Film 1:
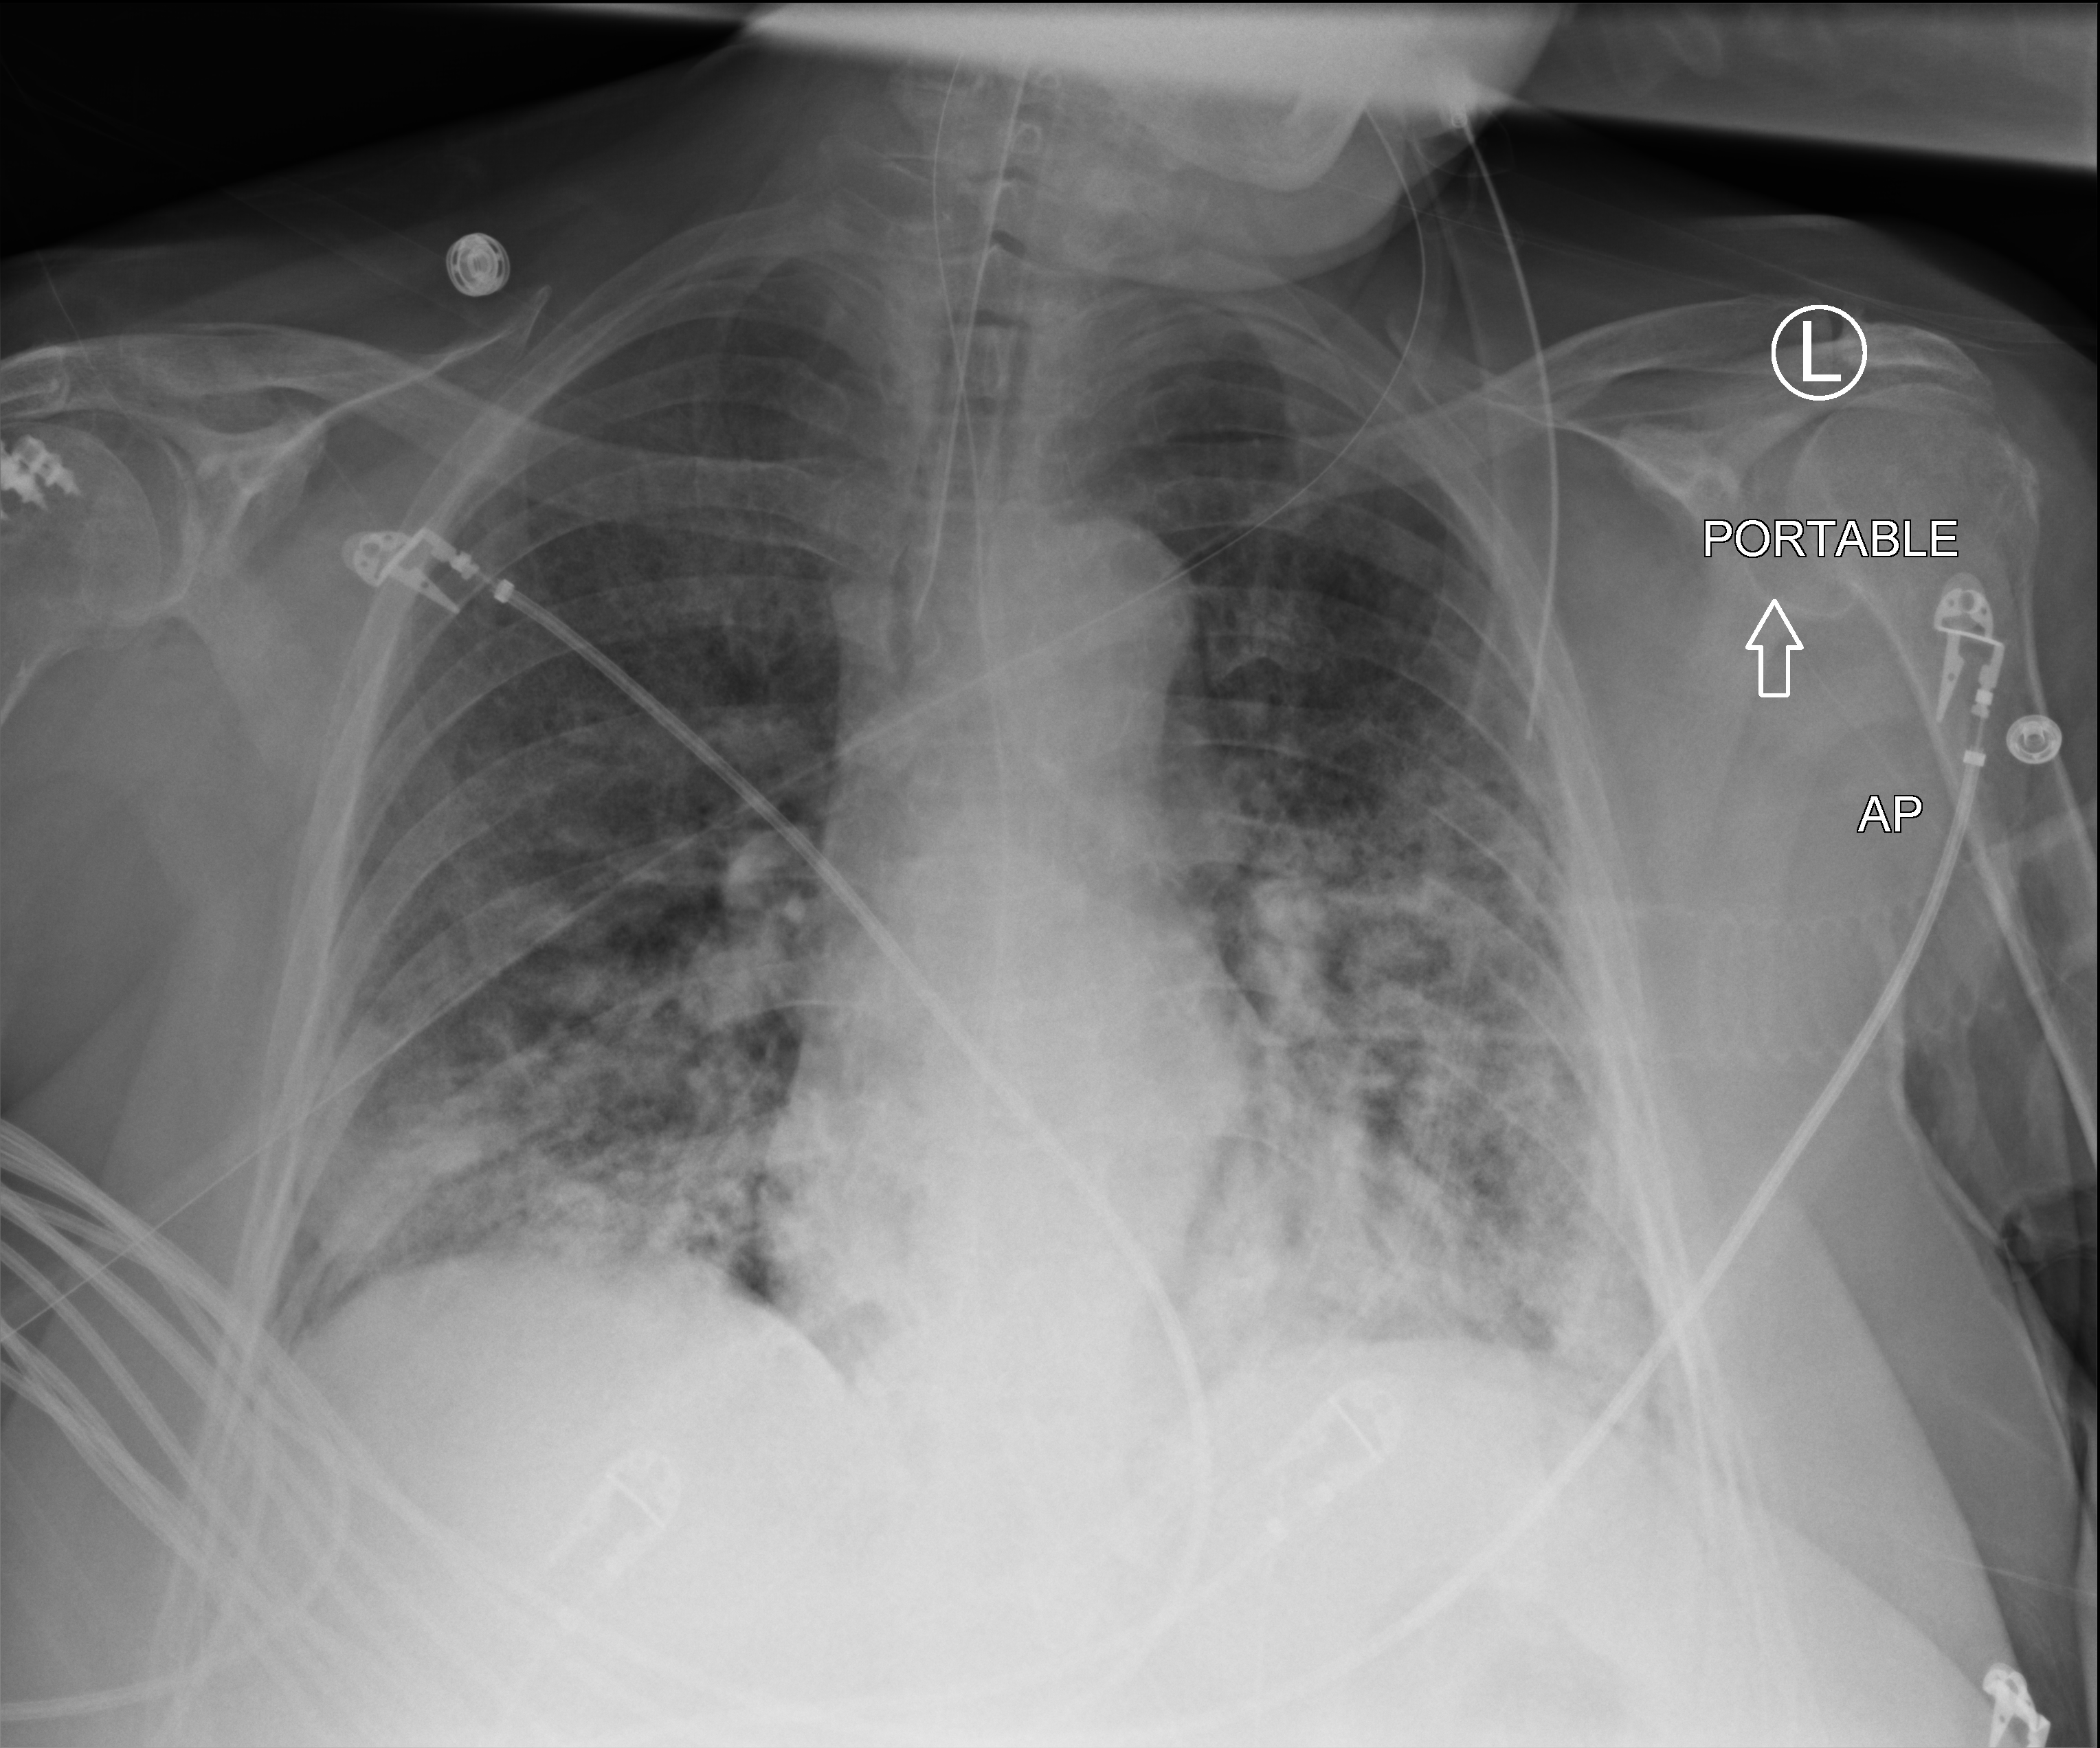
Frontal chest film.
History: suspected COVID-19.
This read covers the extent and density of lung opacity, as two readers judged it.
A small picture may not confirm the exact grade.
Right lung: mixed opacity, mostly ground-glass, involving 51–75%. Left lung: mixed opacity, mostly ground-glass, involving 51–75%.
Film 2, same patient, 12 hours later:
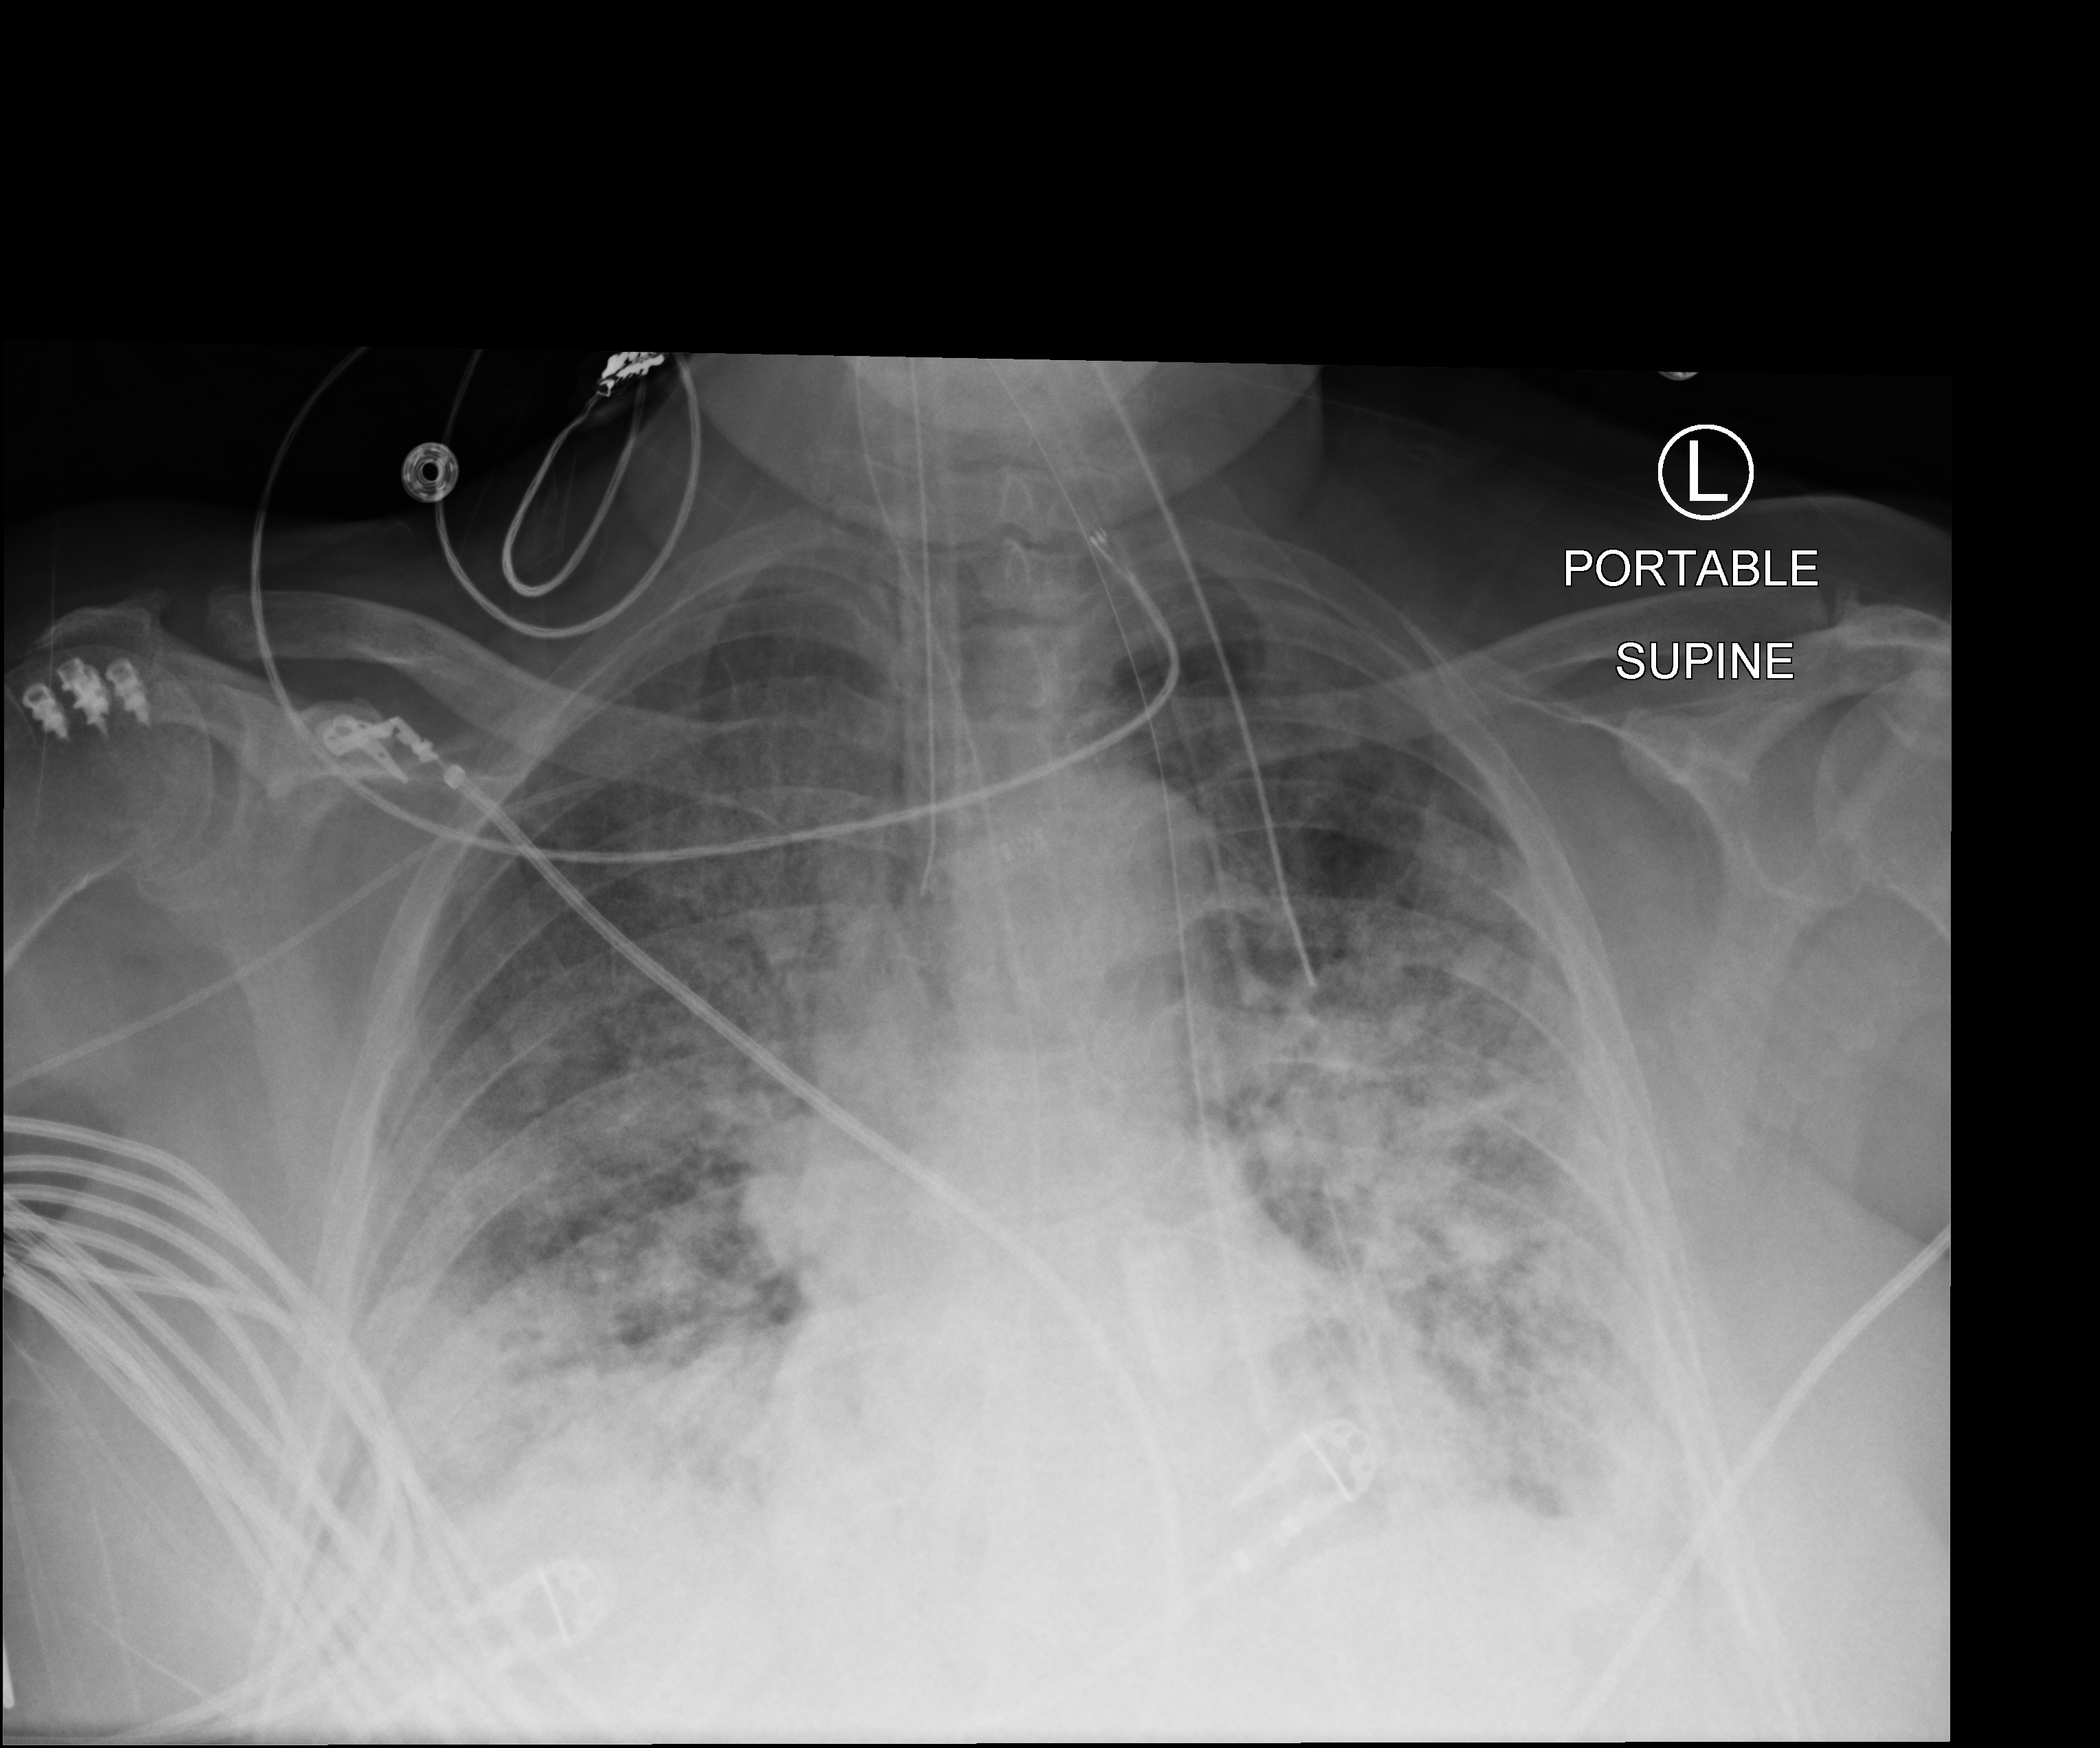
Right lung: mixed opacity, mostly consolidation, involving over 75%. Left lung: mixed opacity, mostly consolidation, involving over 75%.
From the first film to the last, mean total extent rose from 6 to 8 of 8.